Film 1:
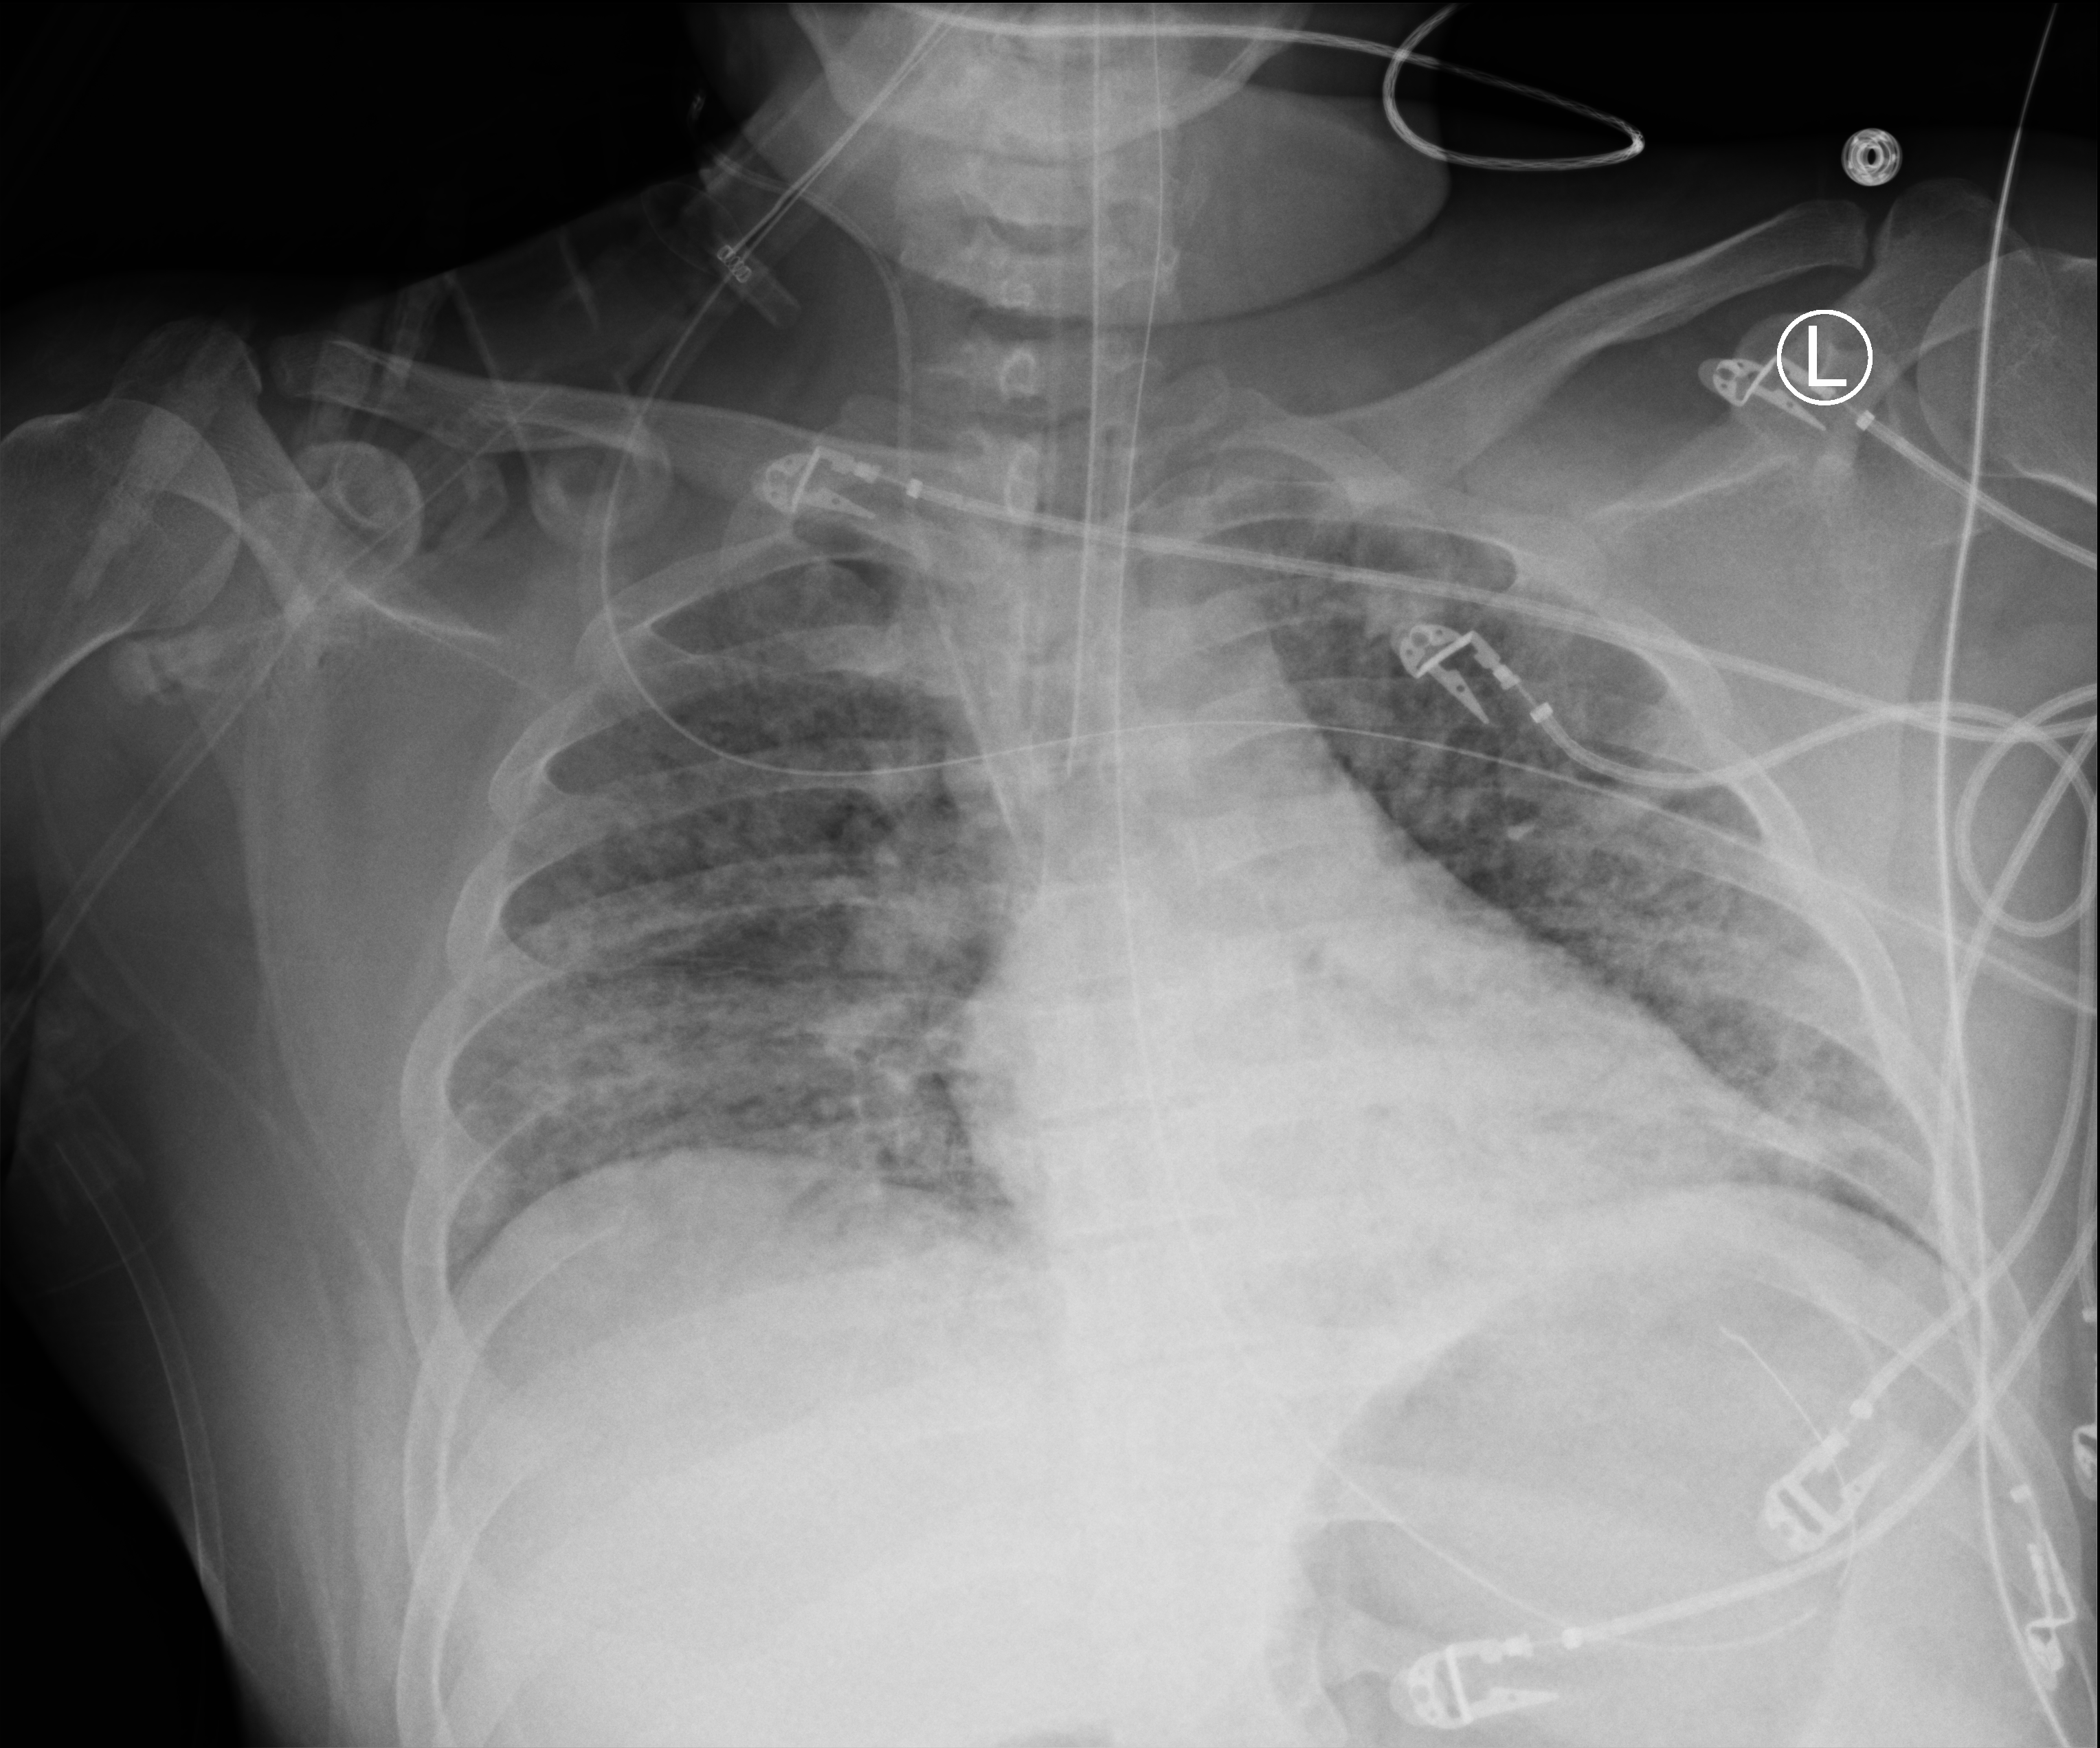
Chest X-ray, frontal view.
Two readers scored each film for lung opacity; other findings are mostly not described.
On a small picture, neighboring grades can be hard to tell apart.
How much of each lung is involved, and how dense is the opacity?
Right lung: mixed opacity, mostly ground-glass, involving over 75%. Left lung: mixed opacity, mostly ground-glass, involving over 75%.
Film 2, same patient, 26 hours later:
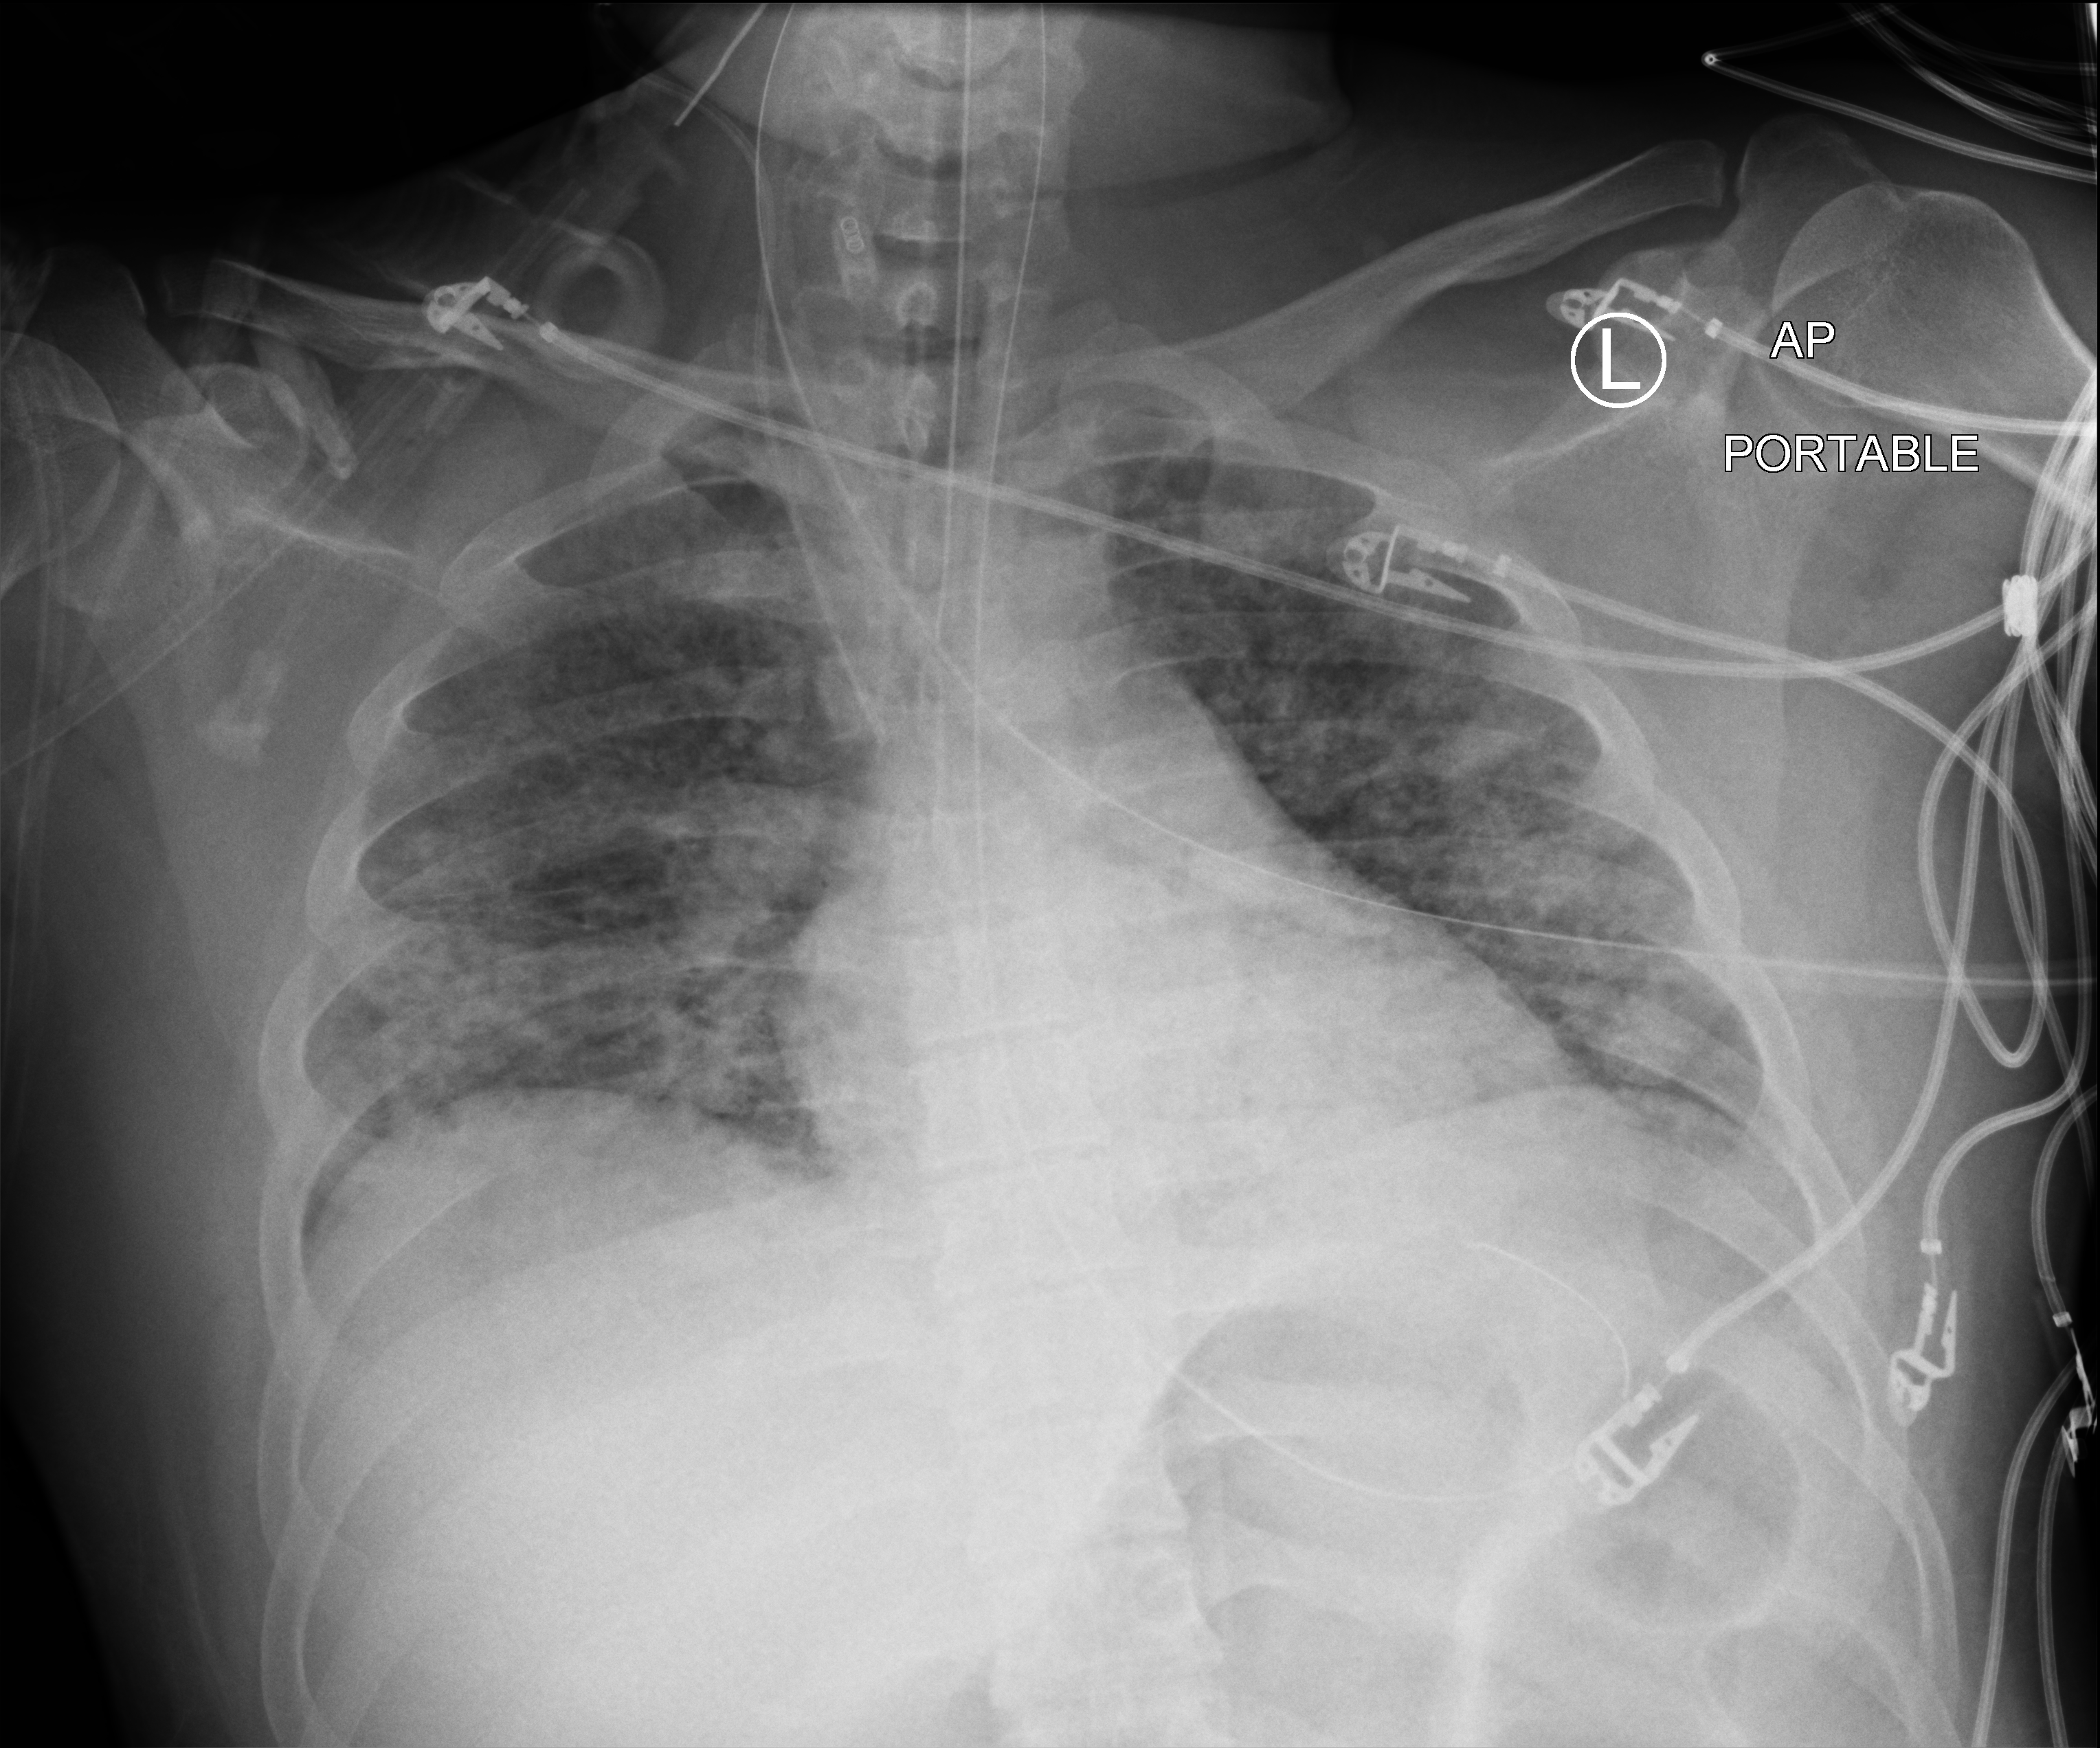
Right lung: mixed opacity, mostly ground-glass, involving over 75%. Left lung: mixed opacity, mostly ground-glass, involving over 75%.
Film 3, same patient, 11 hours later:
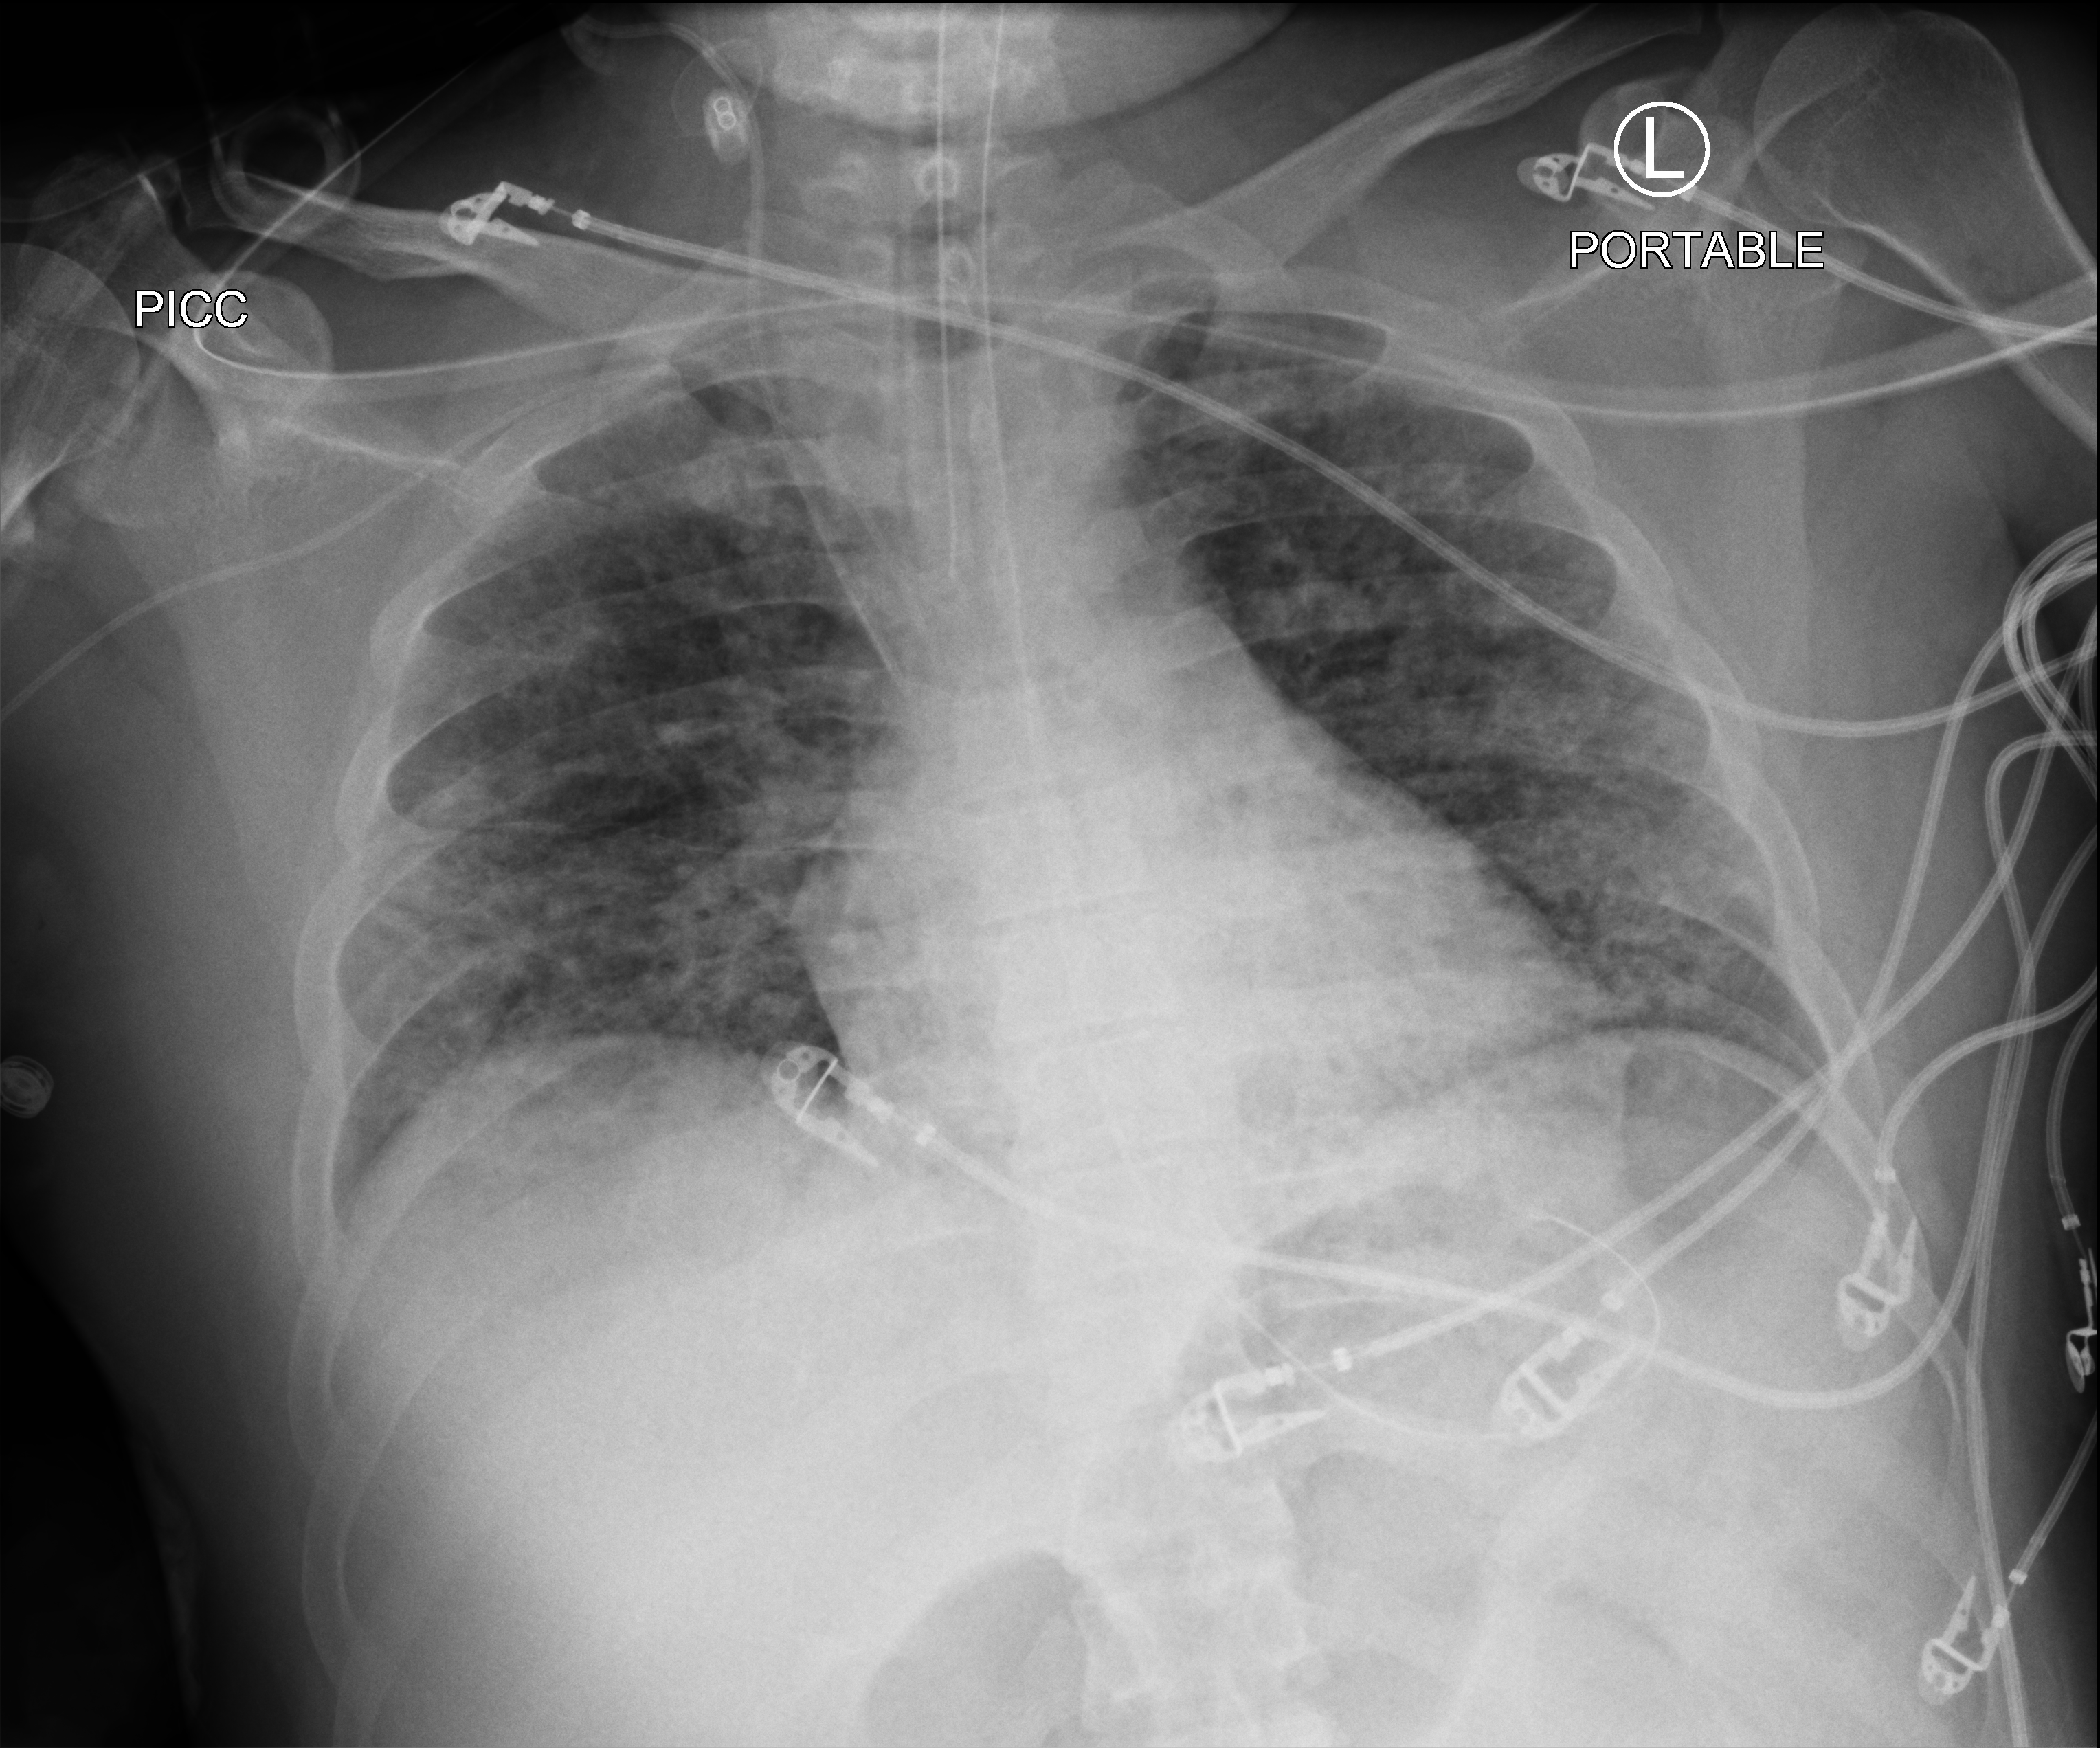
Right lung: mixed opacity, mostly ground-glass, involving 51–100% (readers differ). Left lung: one reader saw ground-glass opacity, involving over 75%; the other saw mixed opacity, mostly ground-glass, involving 51–75%.
Mean total extent fell from 8 of 8 on the first film to 7 on the last.